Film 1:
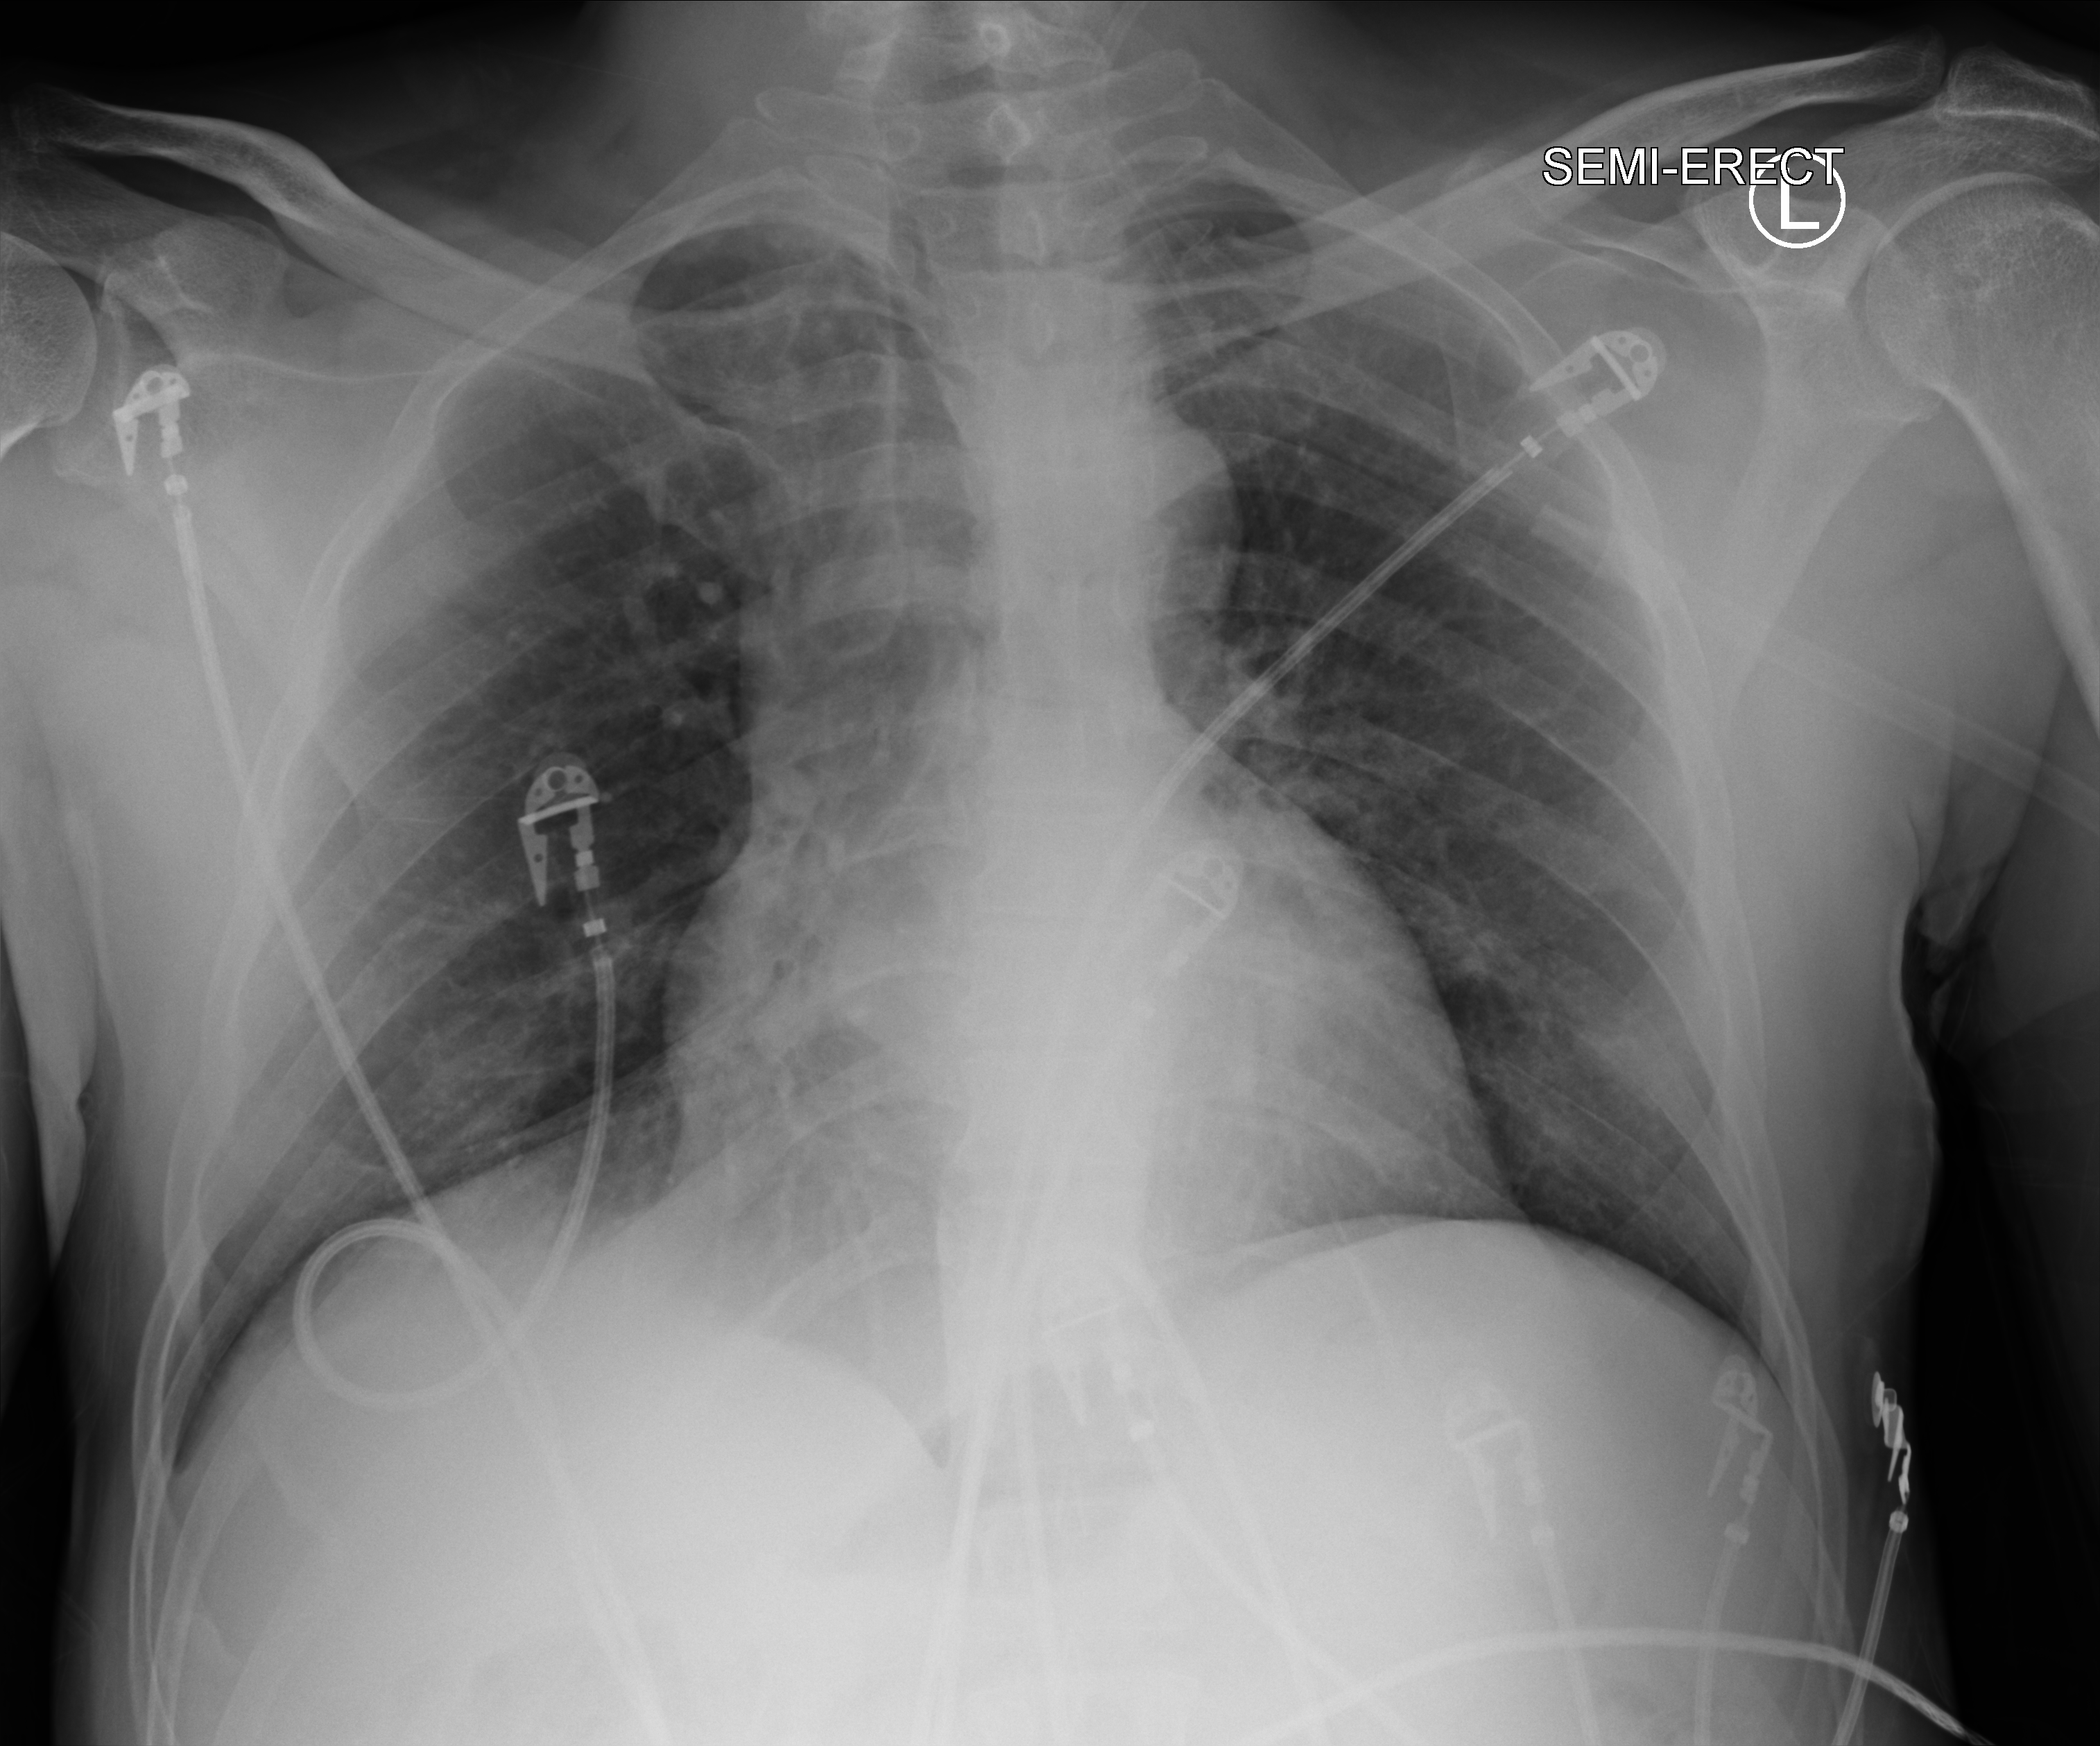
Frontal chest film.
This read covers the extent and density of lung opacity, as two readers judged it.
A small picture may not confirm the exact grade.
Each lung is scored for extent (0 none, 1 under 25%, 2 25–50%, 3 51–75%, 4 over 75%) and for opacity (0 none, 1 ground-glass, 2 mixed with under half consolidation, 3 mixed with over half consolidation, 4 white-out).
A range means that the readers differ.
Right lung extent 0–1, opacity 0–1; left lung extent 0–1, opacity 0–1. Mean totals: extent 1 of 8, opacity 1 of 8.
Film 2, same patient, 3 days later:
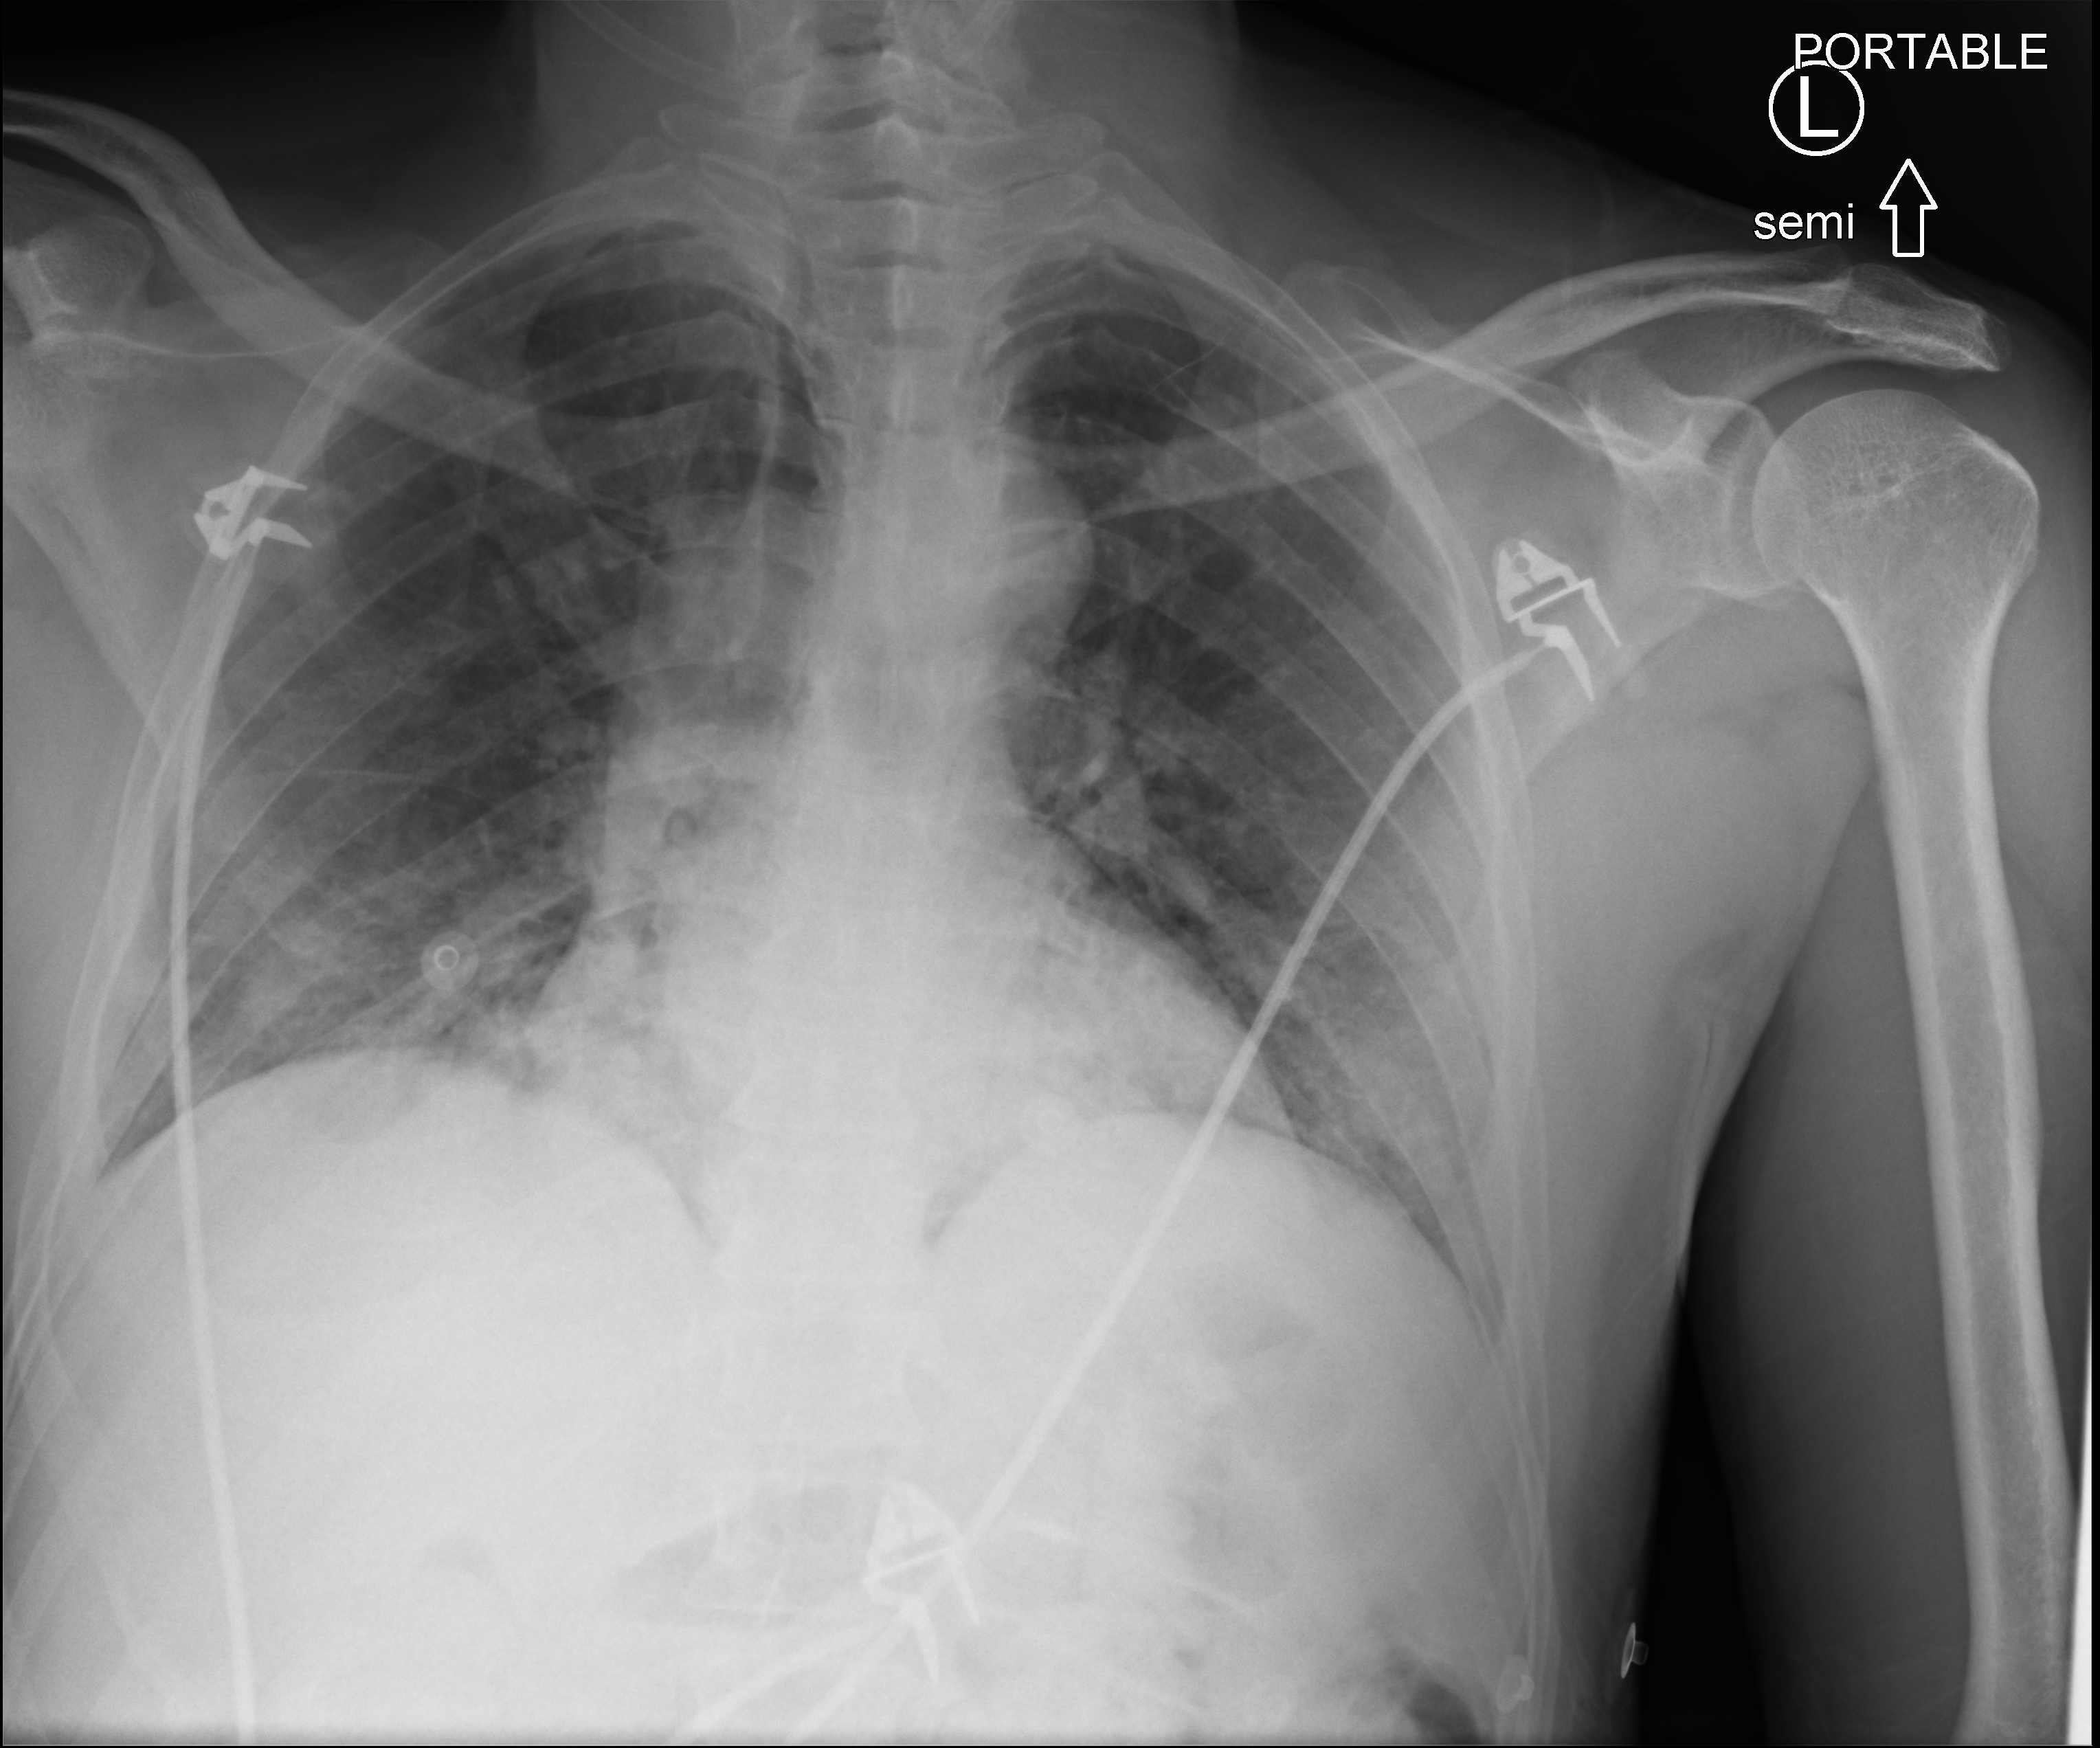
Right lung extent 1, opacity 1–2; left lung extent 1, opacity 1–2. Mean totals: extent 2 of 8, opacity 3 of 8.
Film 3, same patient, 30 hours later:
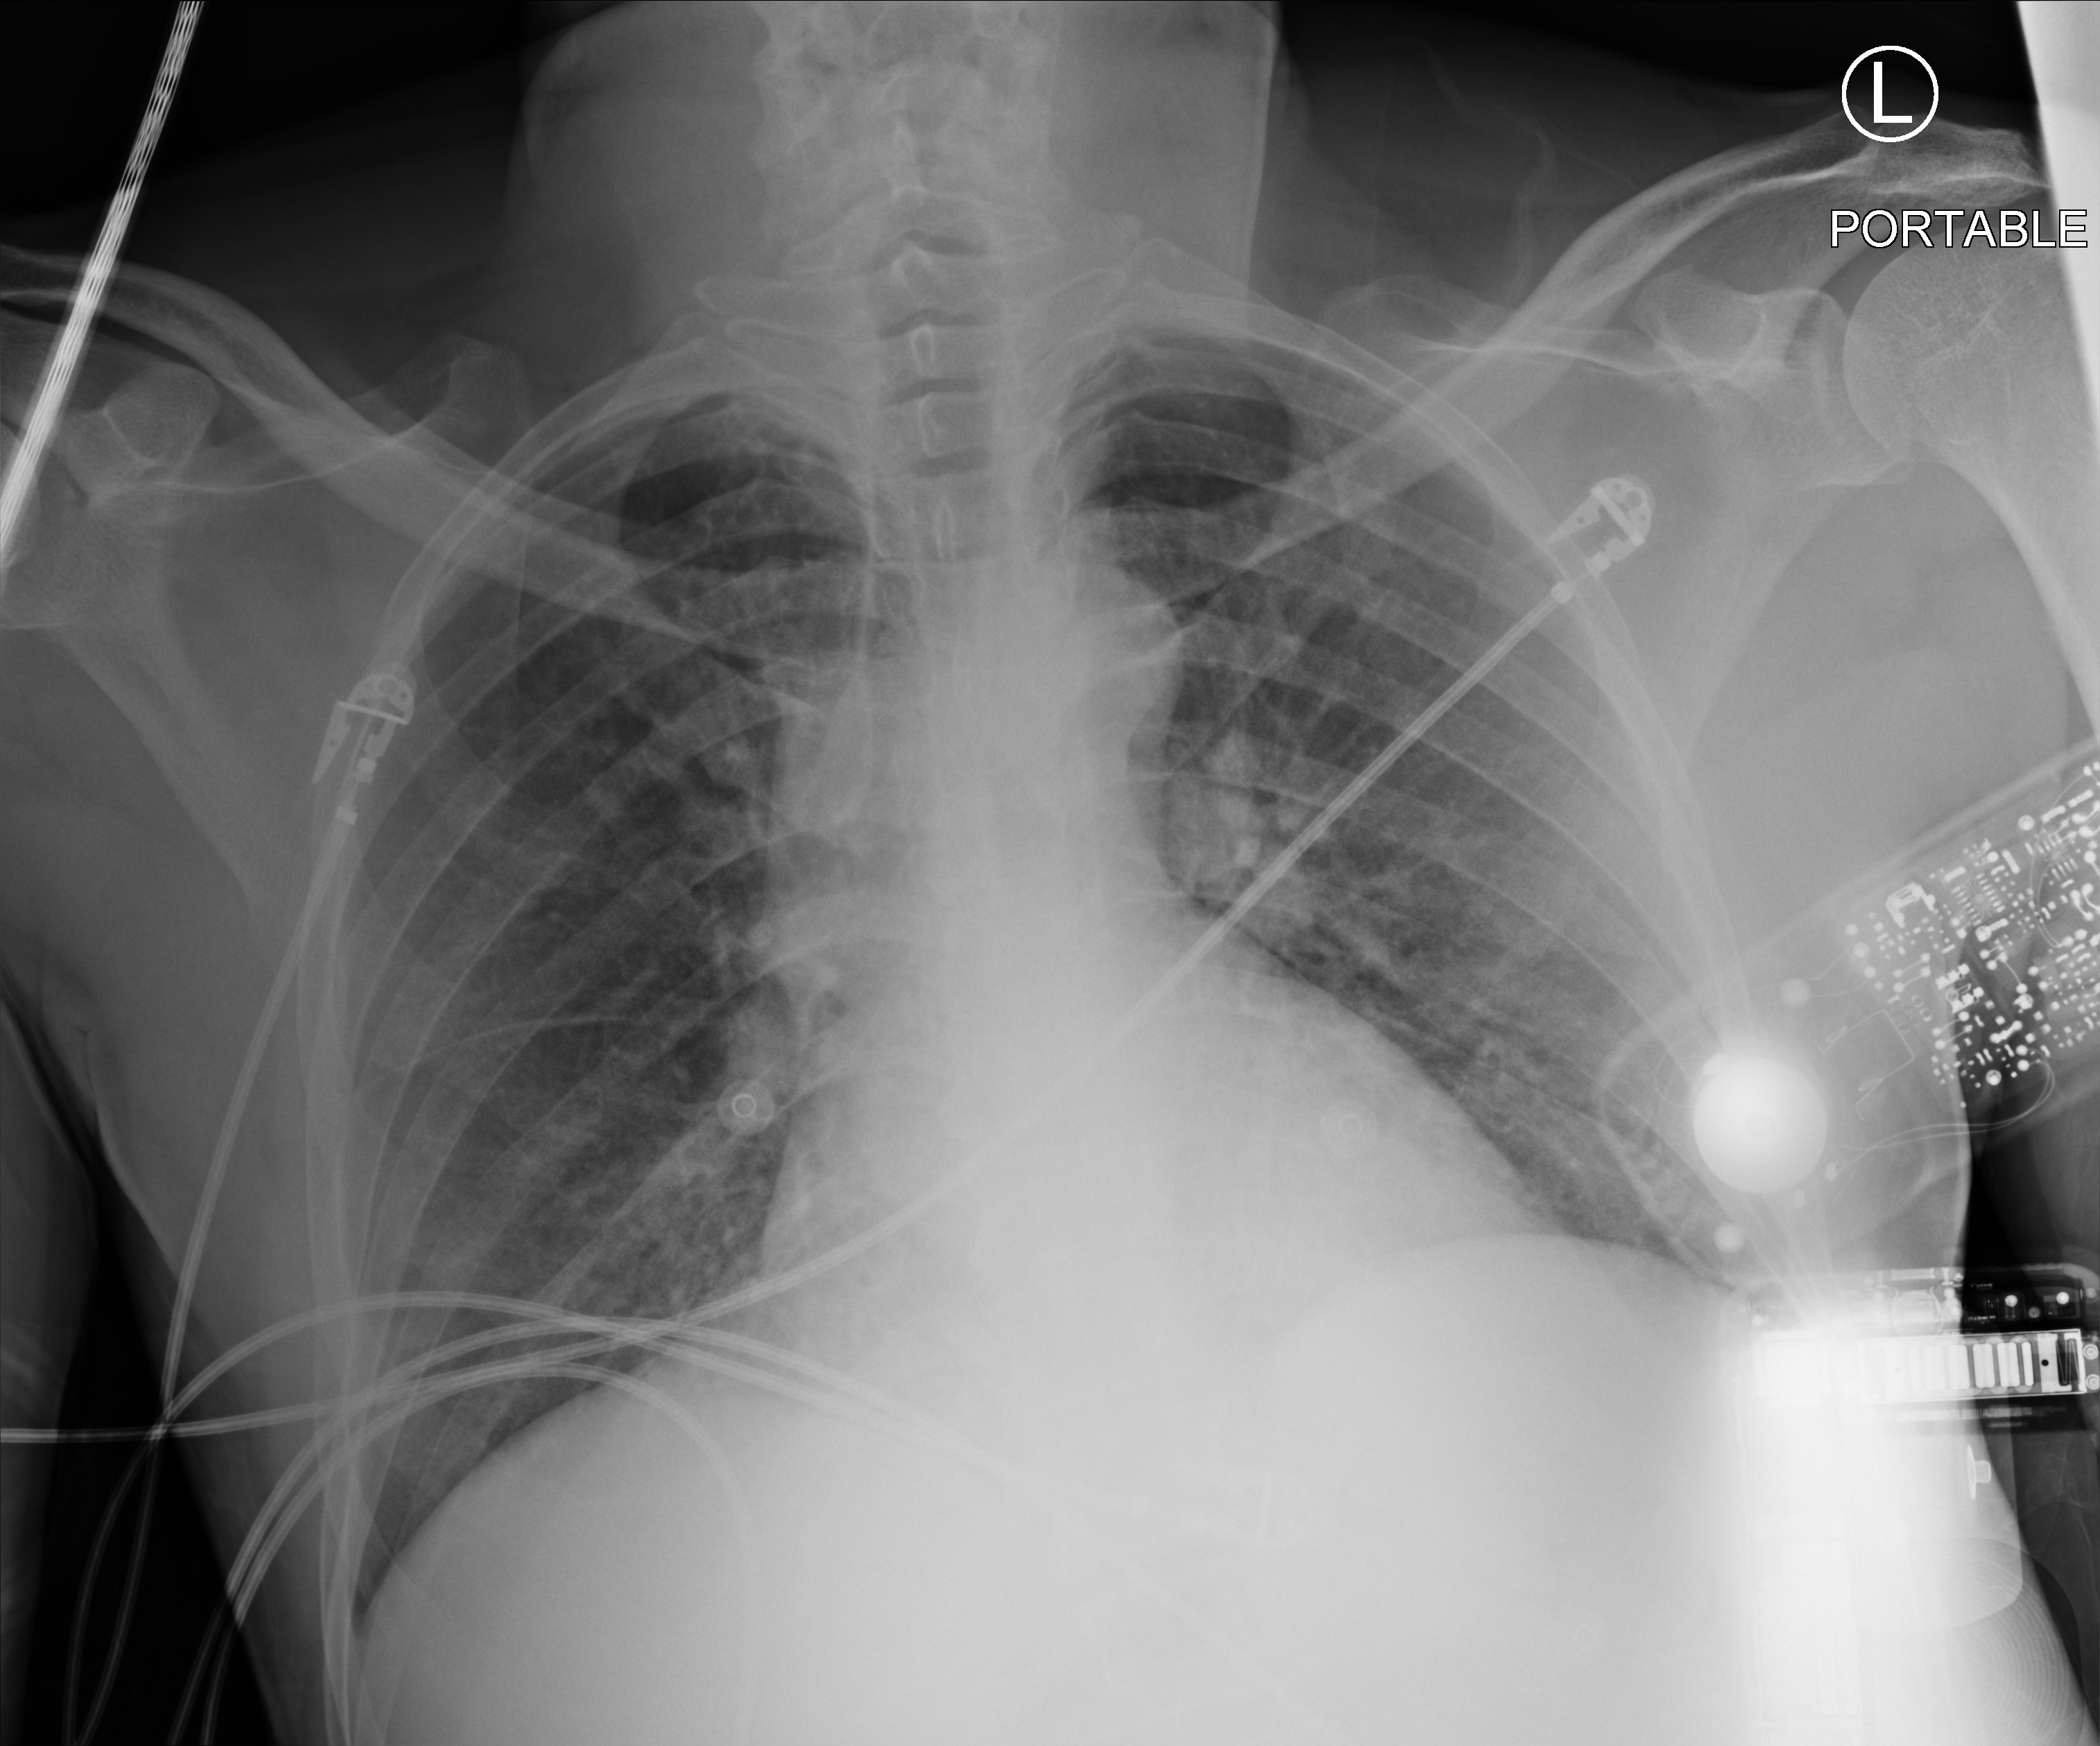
Right lung extent 1, opacity 1; left lung extent 1, opacity 1. Mean totals: extent 2 of 8, opacity 2 of 8.
Mean total extent rose from 1 of 8 on the first film to 2 on the last.